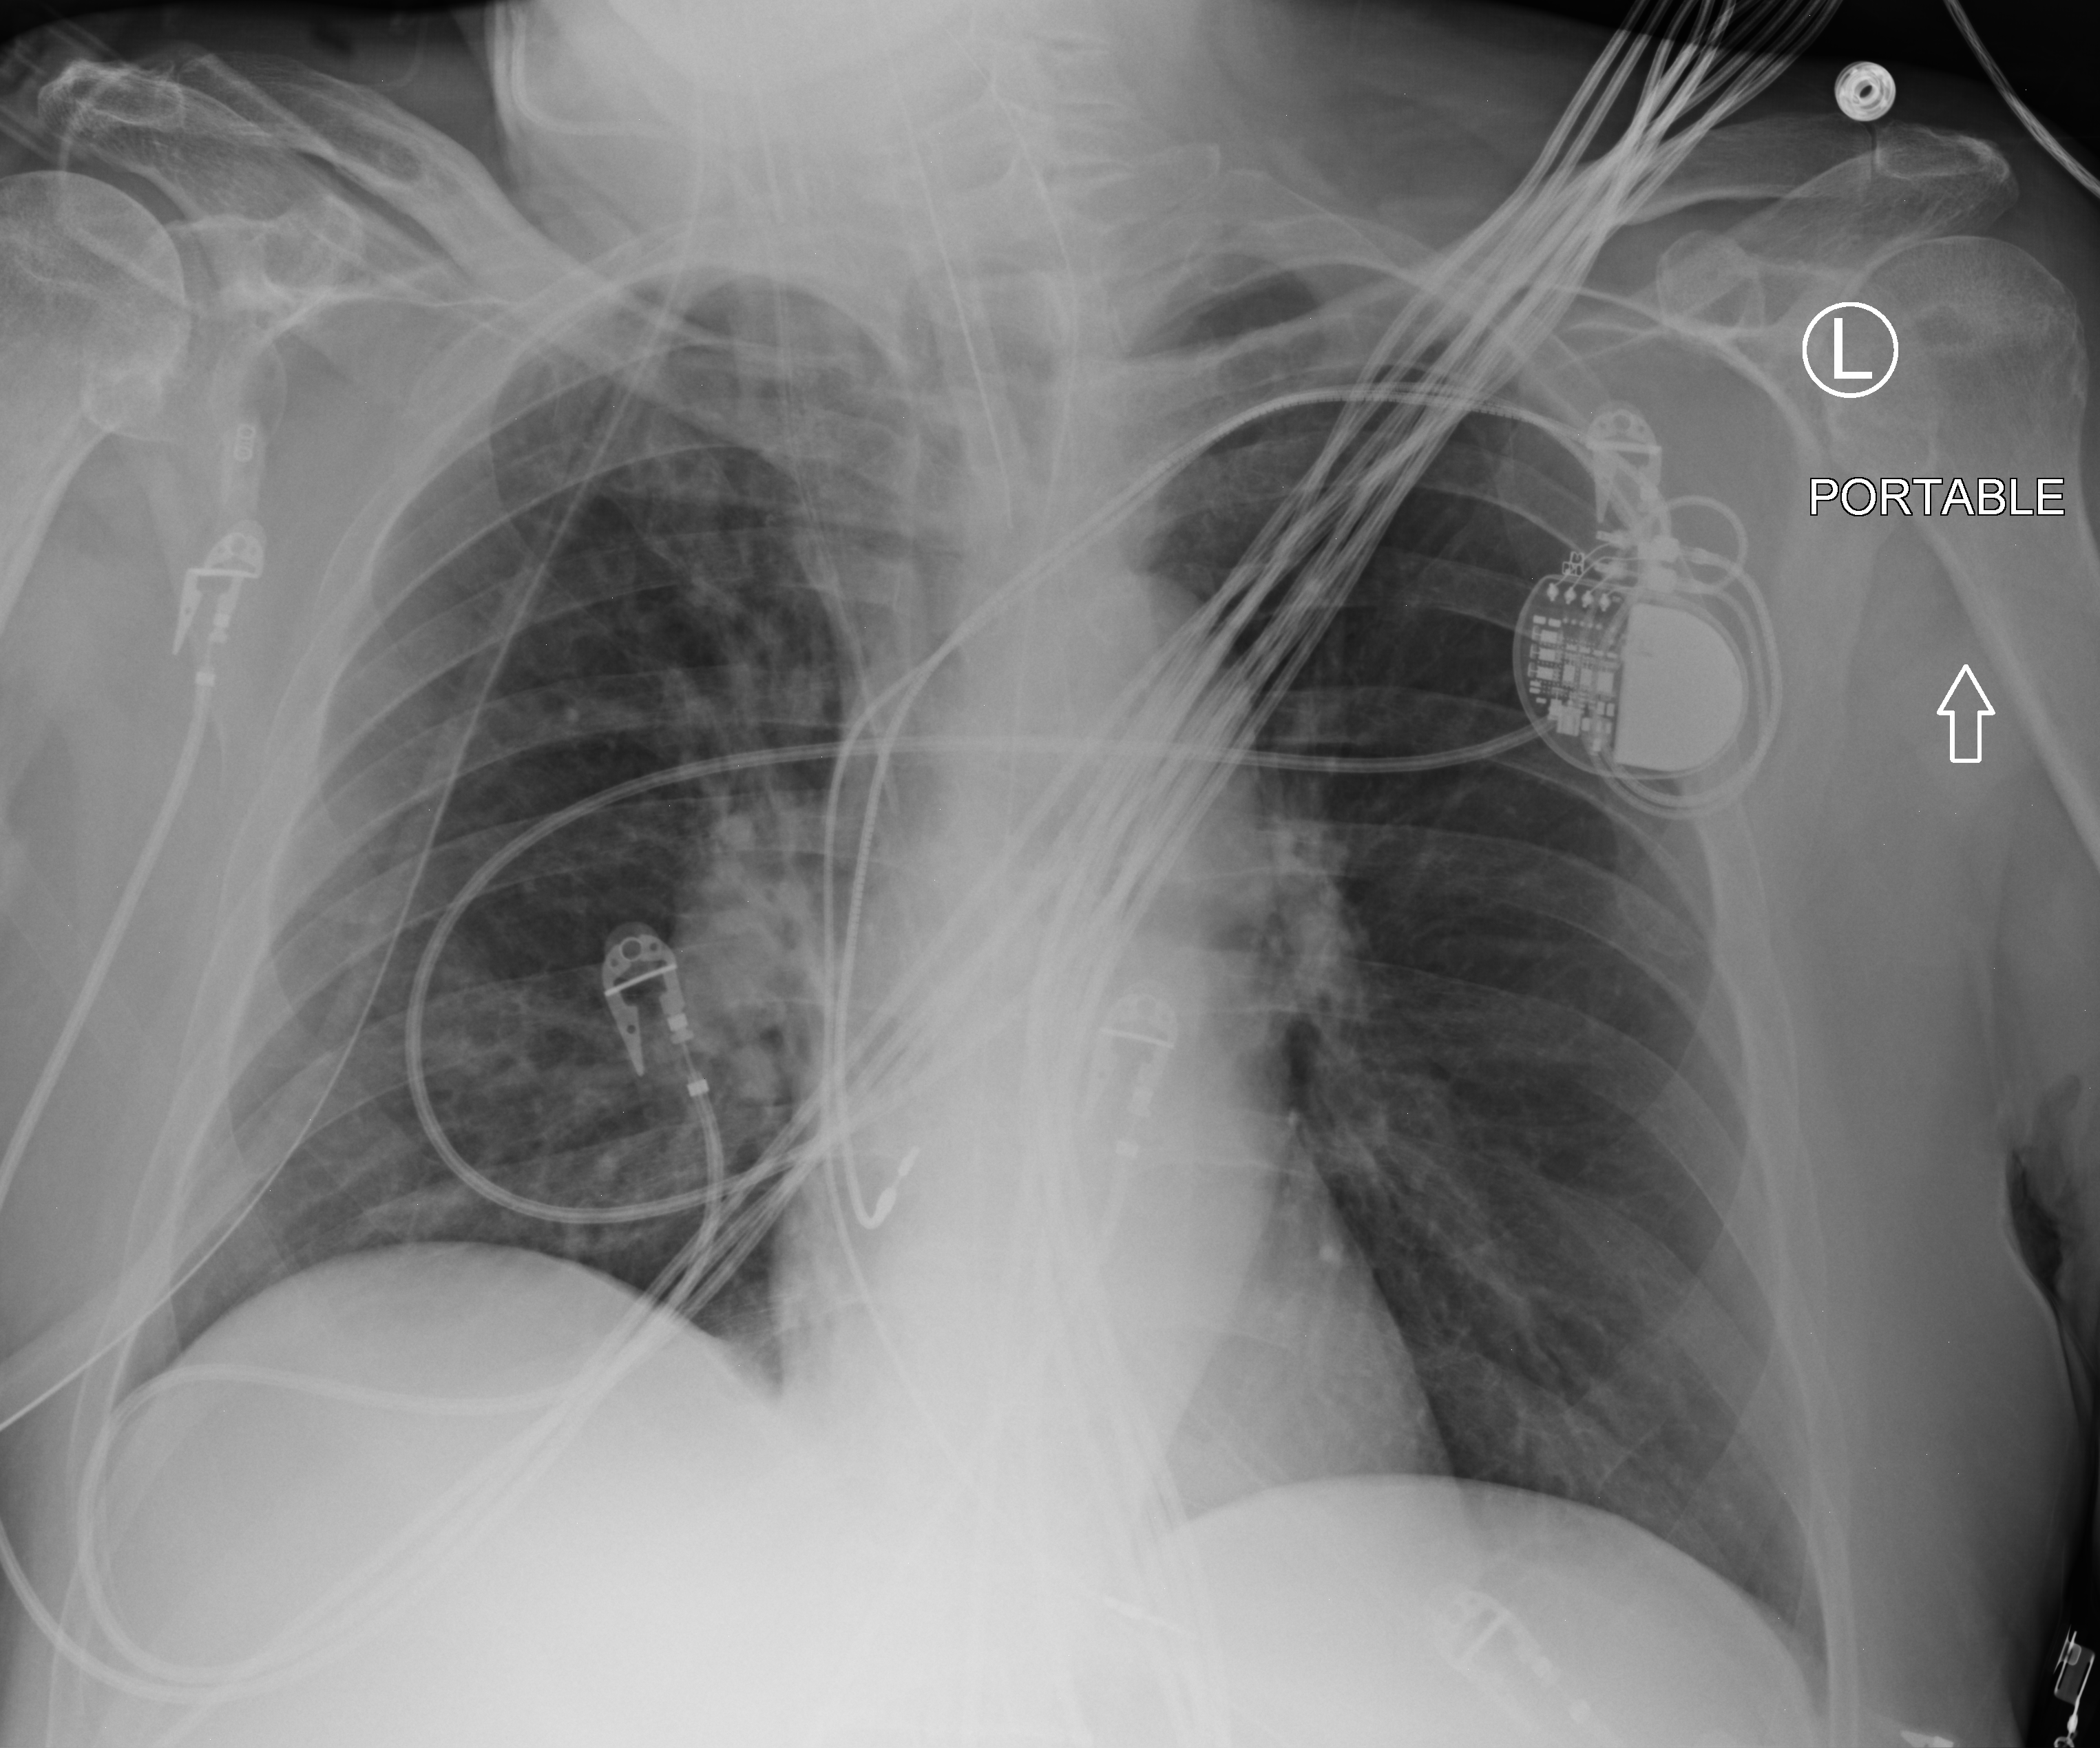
Chest X-ray, frontal view.
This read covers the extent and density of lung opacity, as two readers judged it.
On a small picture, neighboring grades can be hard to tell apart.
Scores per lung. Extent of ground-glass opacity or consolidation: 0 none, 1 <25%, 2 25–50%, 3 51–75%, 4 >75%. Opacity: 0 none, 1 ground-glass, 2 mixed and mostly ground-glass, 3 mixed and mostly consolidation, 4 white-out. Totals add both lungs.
Reader 1: extent right 2, left 0 (total 2); opacity right 1, left 0 (total 1).
Reader 2: extent right 3, left 0 (total 3); opacity right 2, left 0 (total 2).